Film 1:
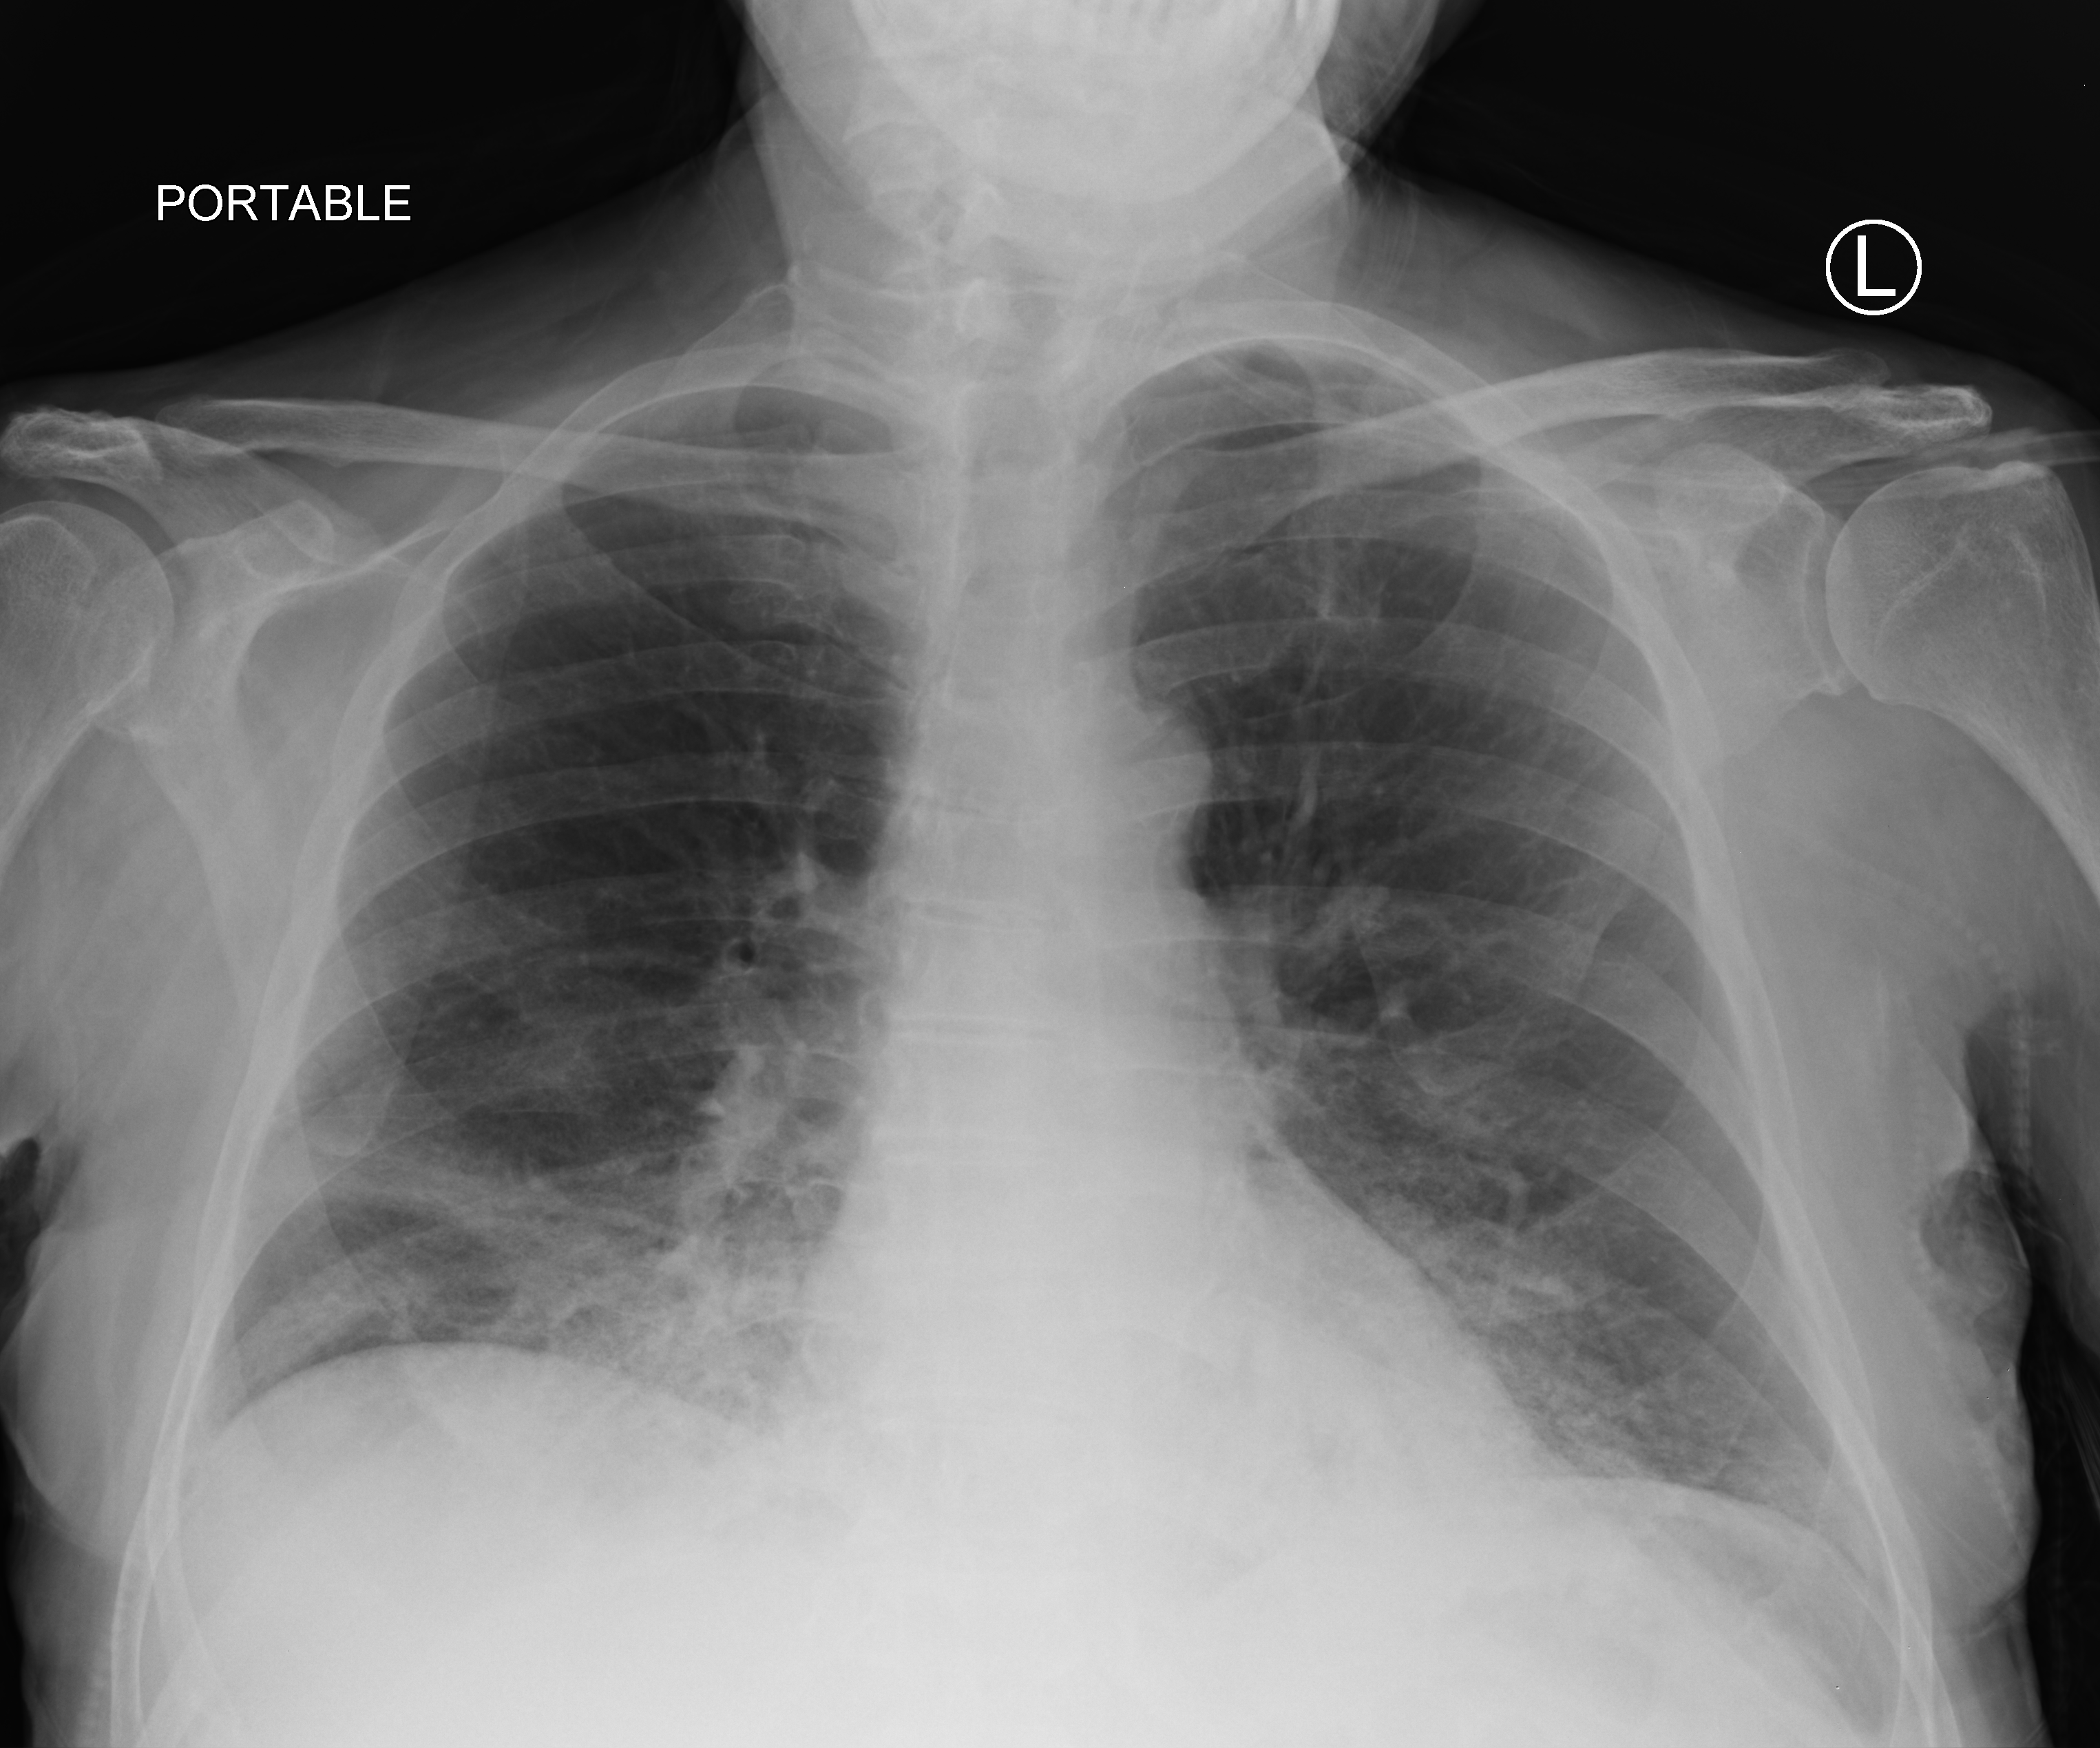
Frontal chest radiograph.
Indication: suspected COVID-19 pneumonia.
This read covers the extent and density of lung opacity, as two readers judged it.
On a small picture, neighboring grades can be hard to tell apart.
Right lung: mixed opacity, mostly ground-glass, involving under 25%. Left lung: one reader saw mixed opacity, mostly ground-glass, involving under 25%; the other saw ground-glass opacity, involving under 25%.
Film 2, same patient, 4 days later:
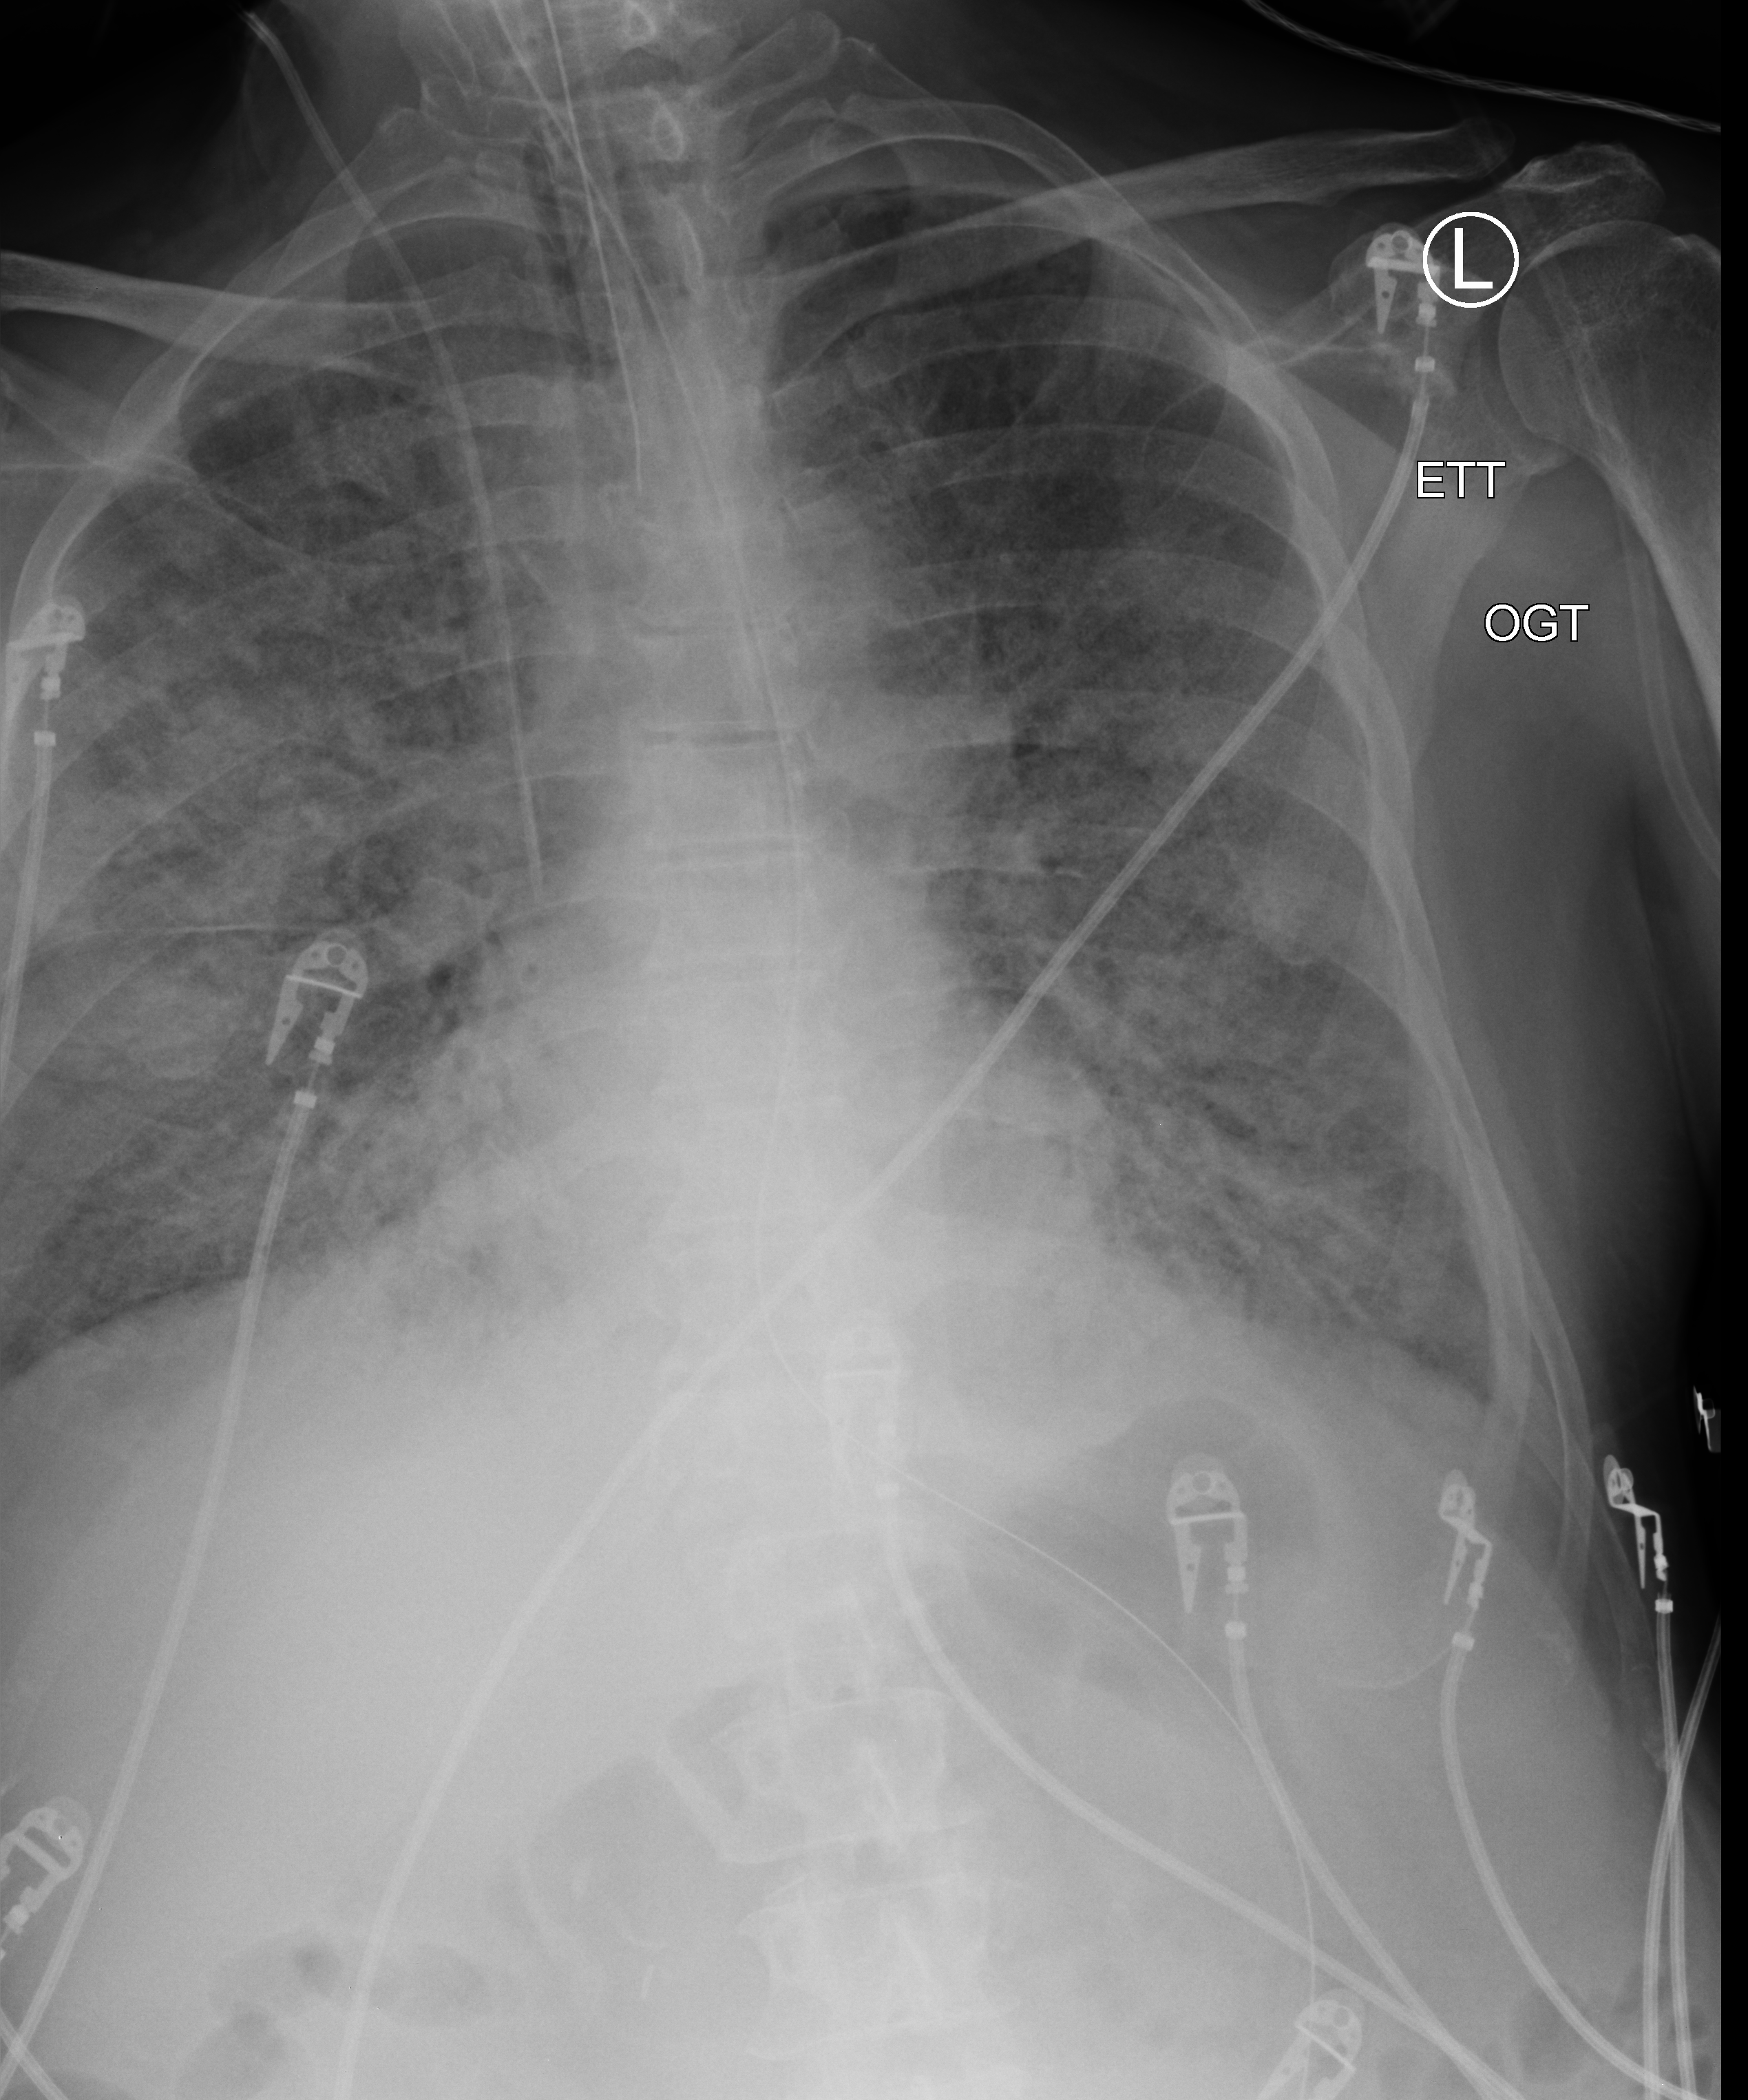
Right lung: one reader saw mixed opacity, mostly consolidation, involving over 75%; the other saw mixed opacity, mostly ground-glass, involving over 75%. Left lung: one reader saw mixed opacity, mostly consolidation, involving over 75%; the other saw mixed opacity, mostly ground-glass, involving over 75%.
From the first film to the last, mean total extent rose from 2 to 8 of 8.